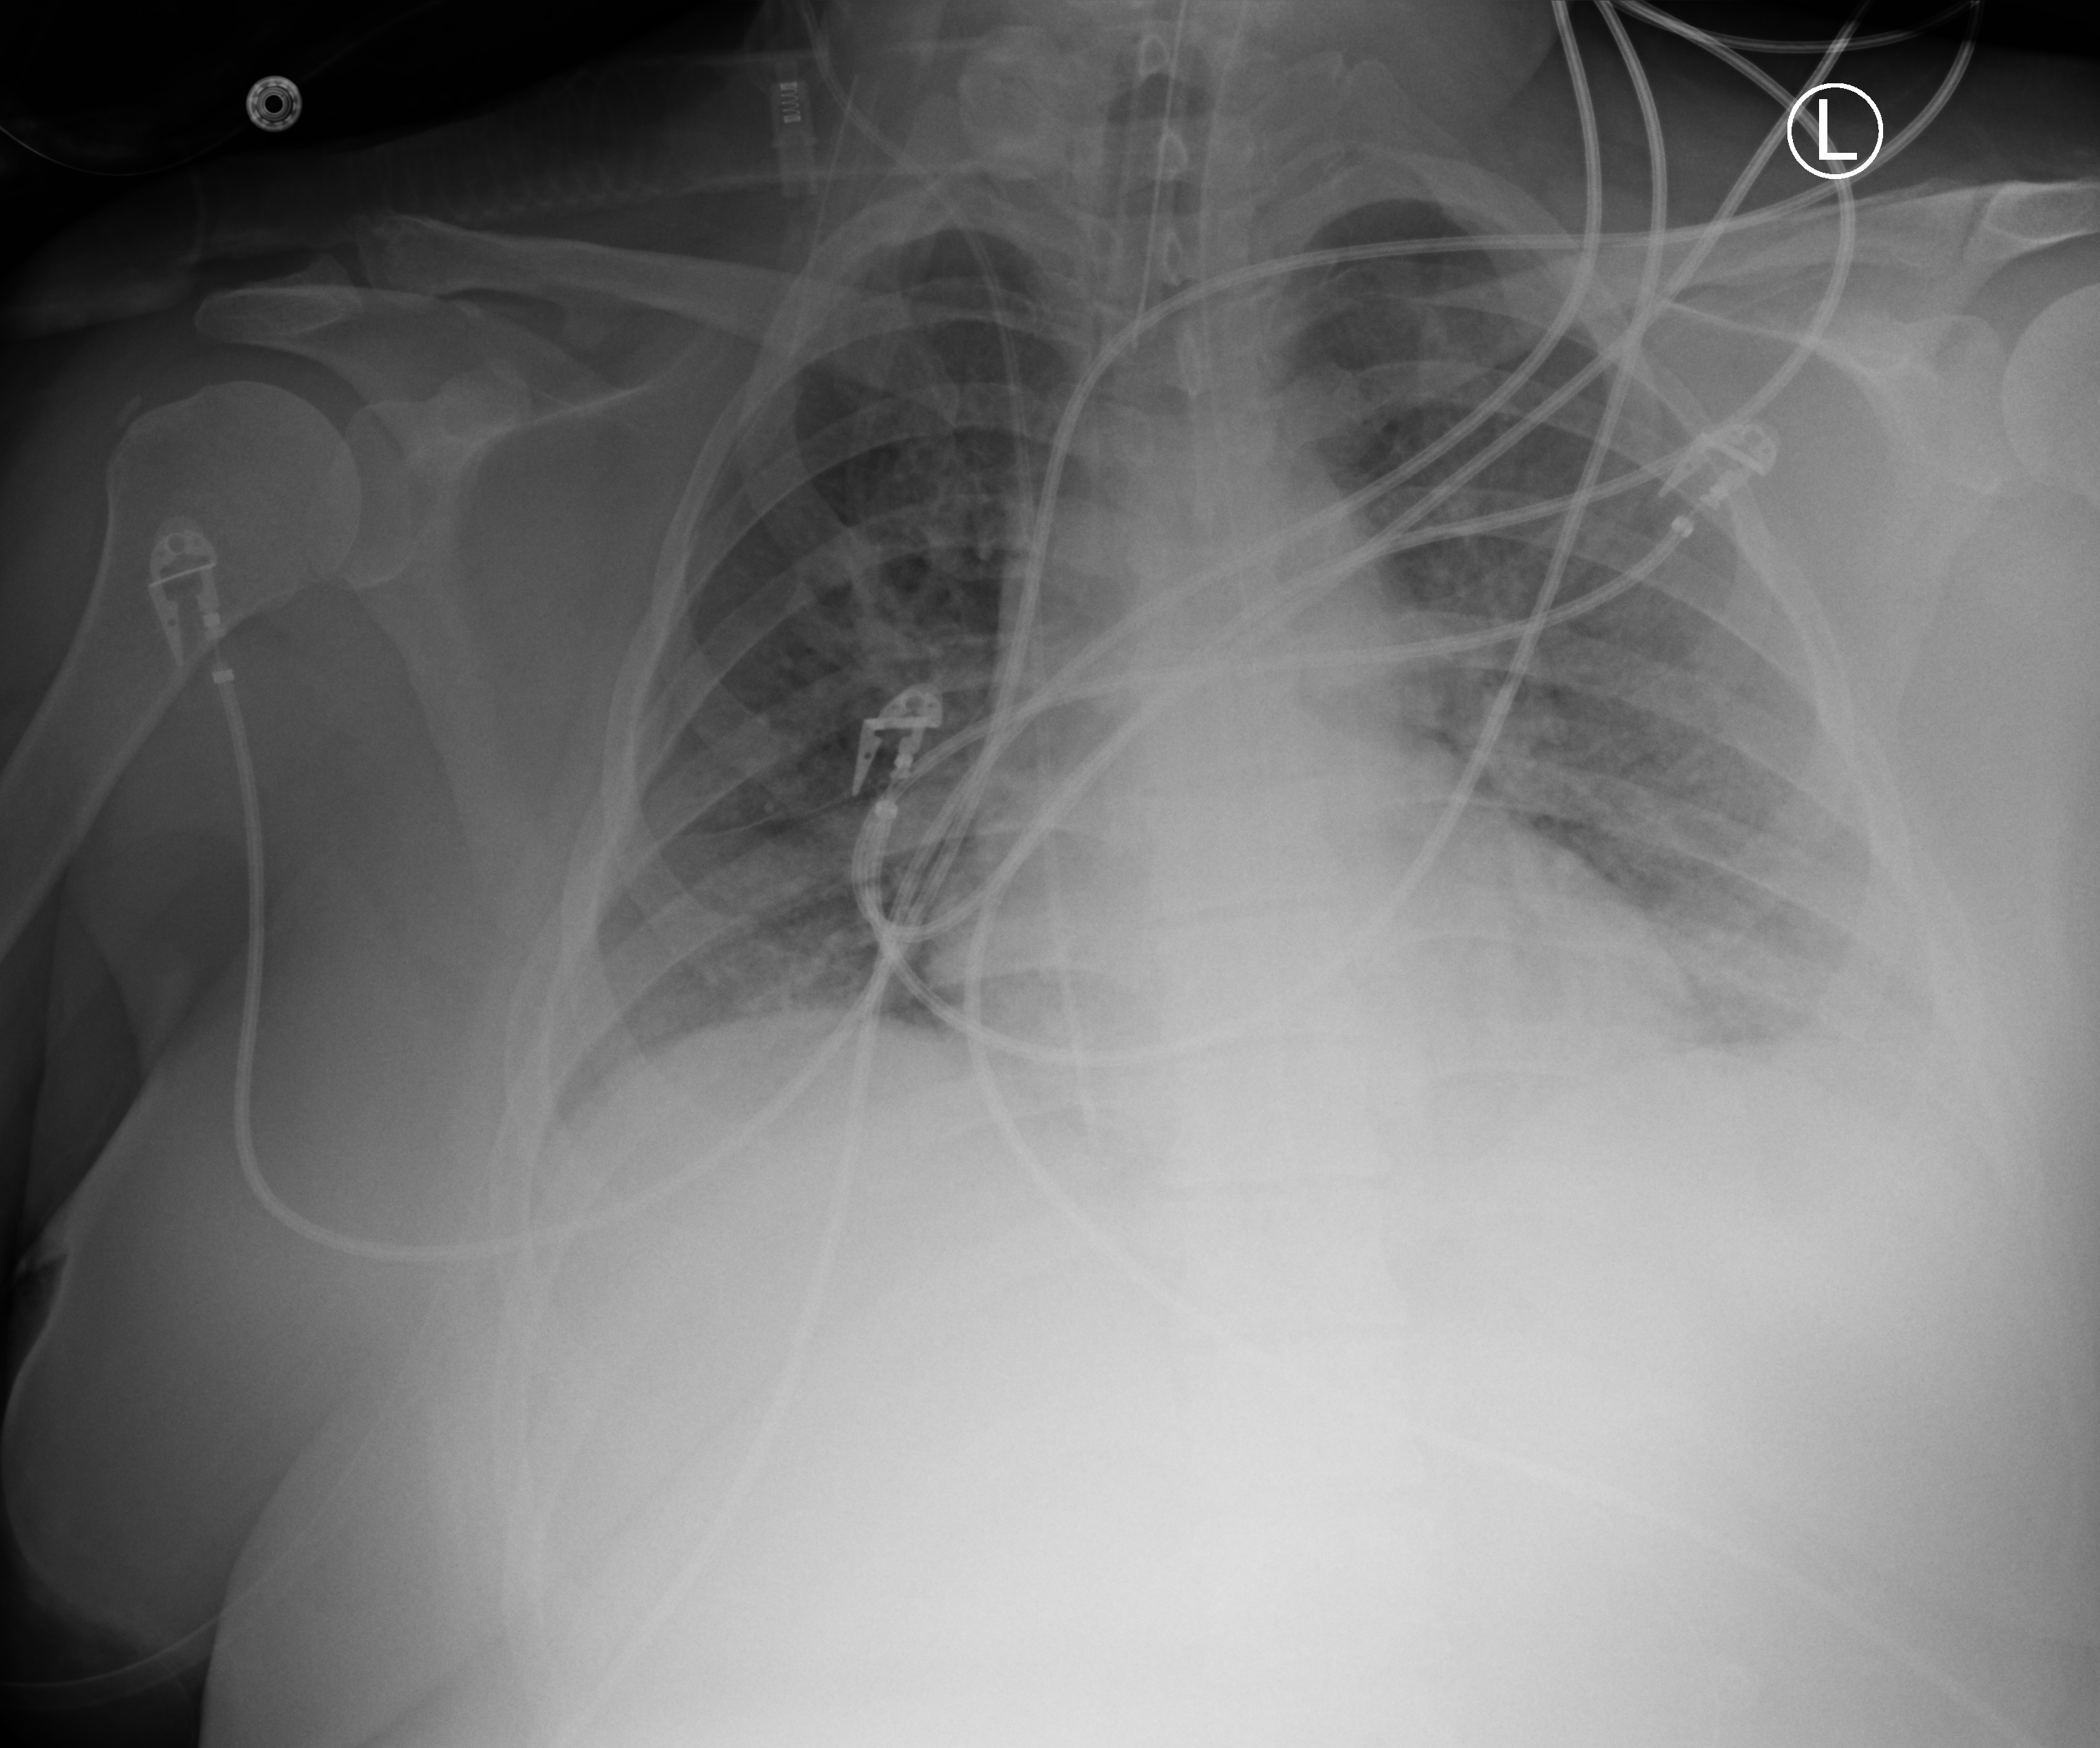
Frontal chest film.
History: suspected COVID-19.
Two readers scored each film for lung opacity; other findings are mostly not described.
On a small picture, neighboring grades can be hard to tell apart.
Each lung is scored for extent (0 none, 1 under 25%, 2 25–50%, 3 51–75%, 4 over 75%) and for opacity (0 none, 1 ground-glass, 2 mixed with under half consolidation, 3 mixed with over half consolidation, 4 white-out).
Reader 1: extent right 1, left 2 (total 3); opacity right 1, left 1 (total 2).
Reader 2: extent right 2, left 3 (total 5); opacity right 1, left 1 (total 2).